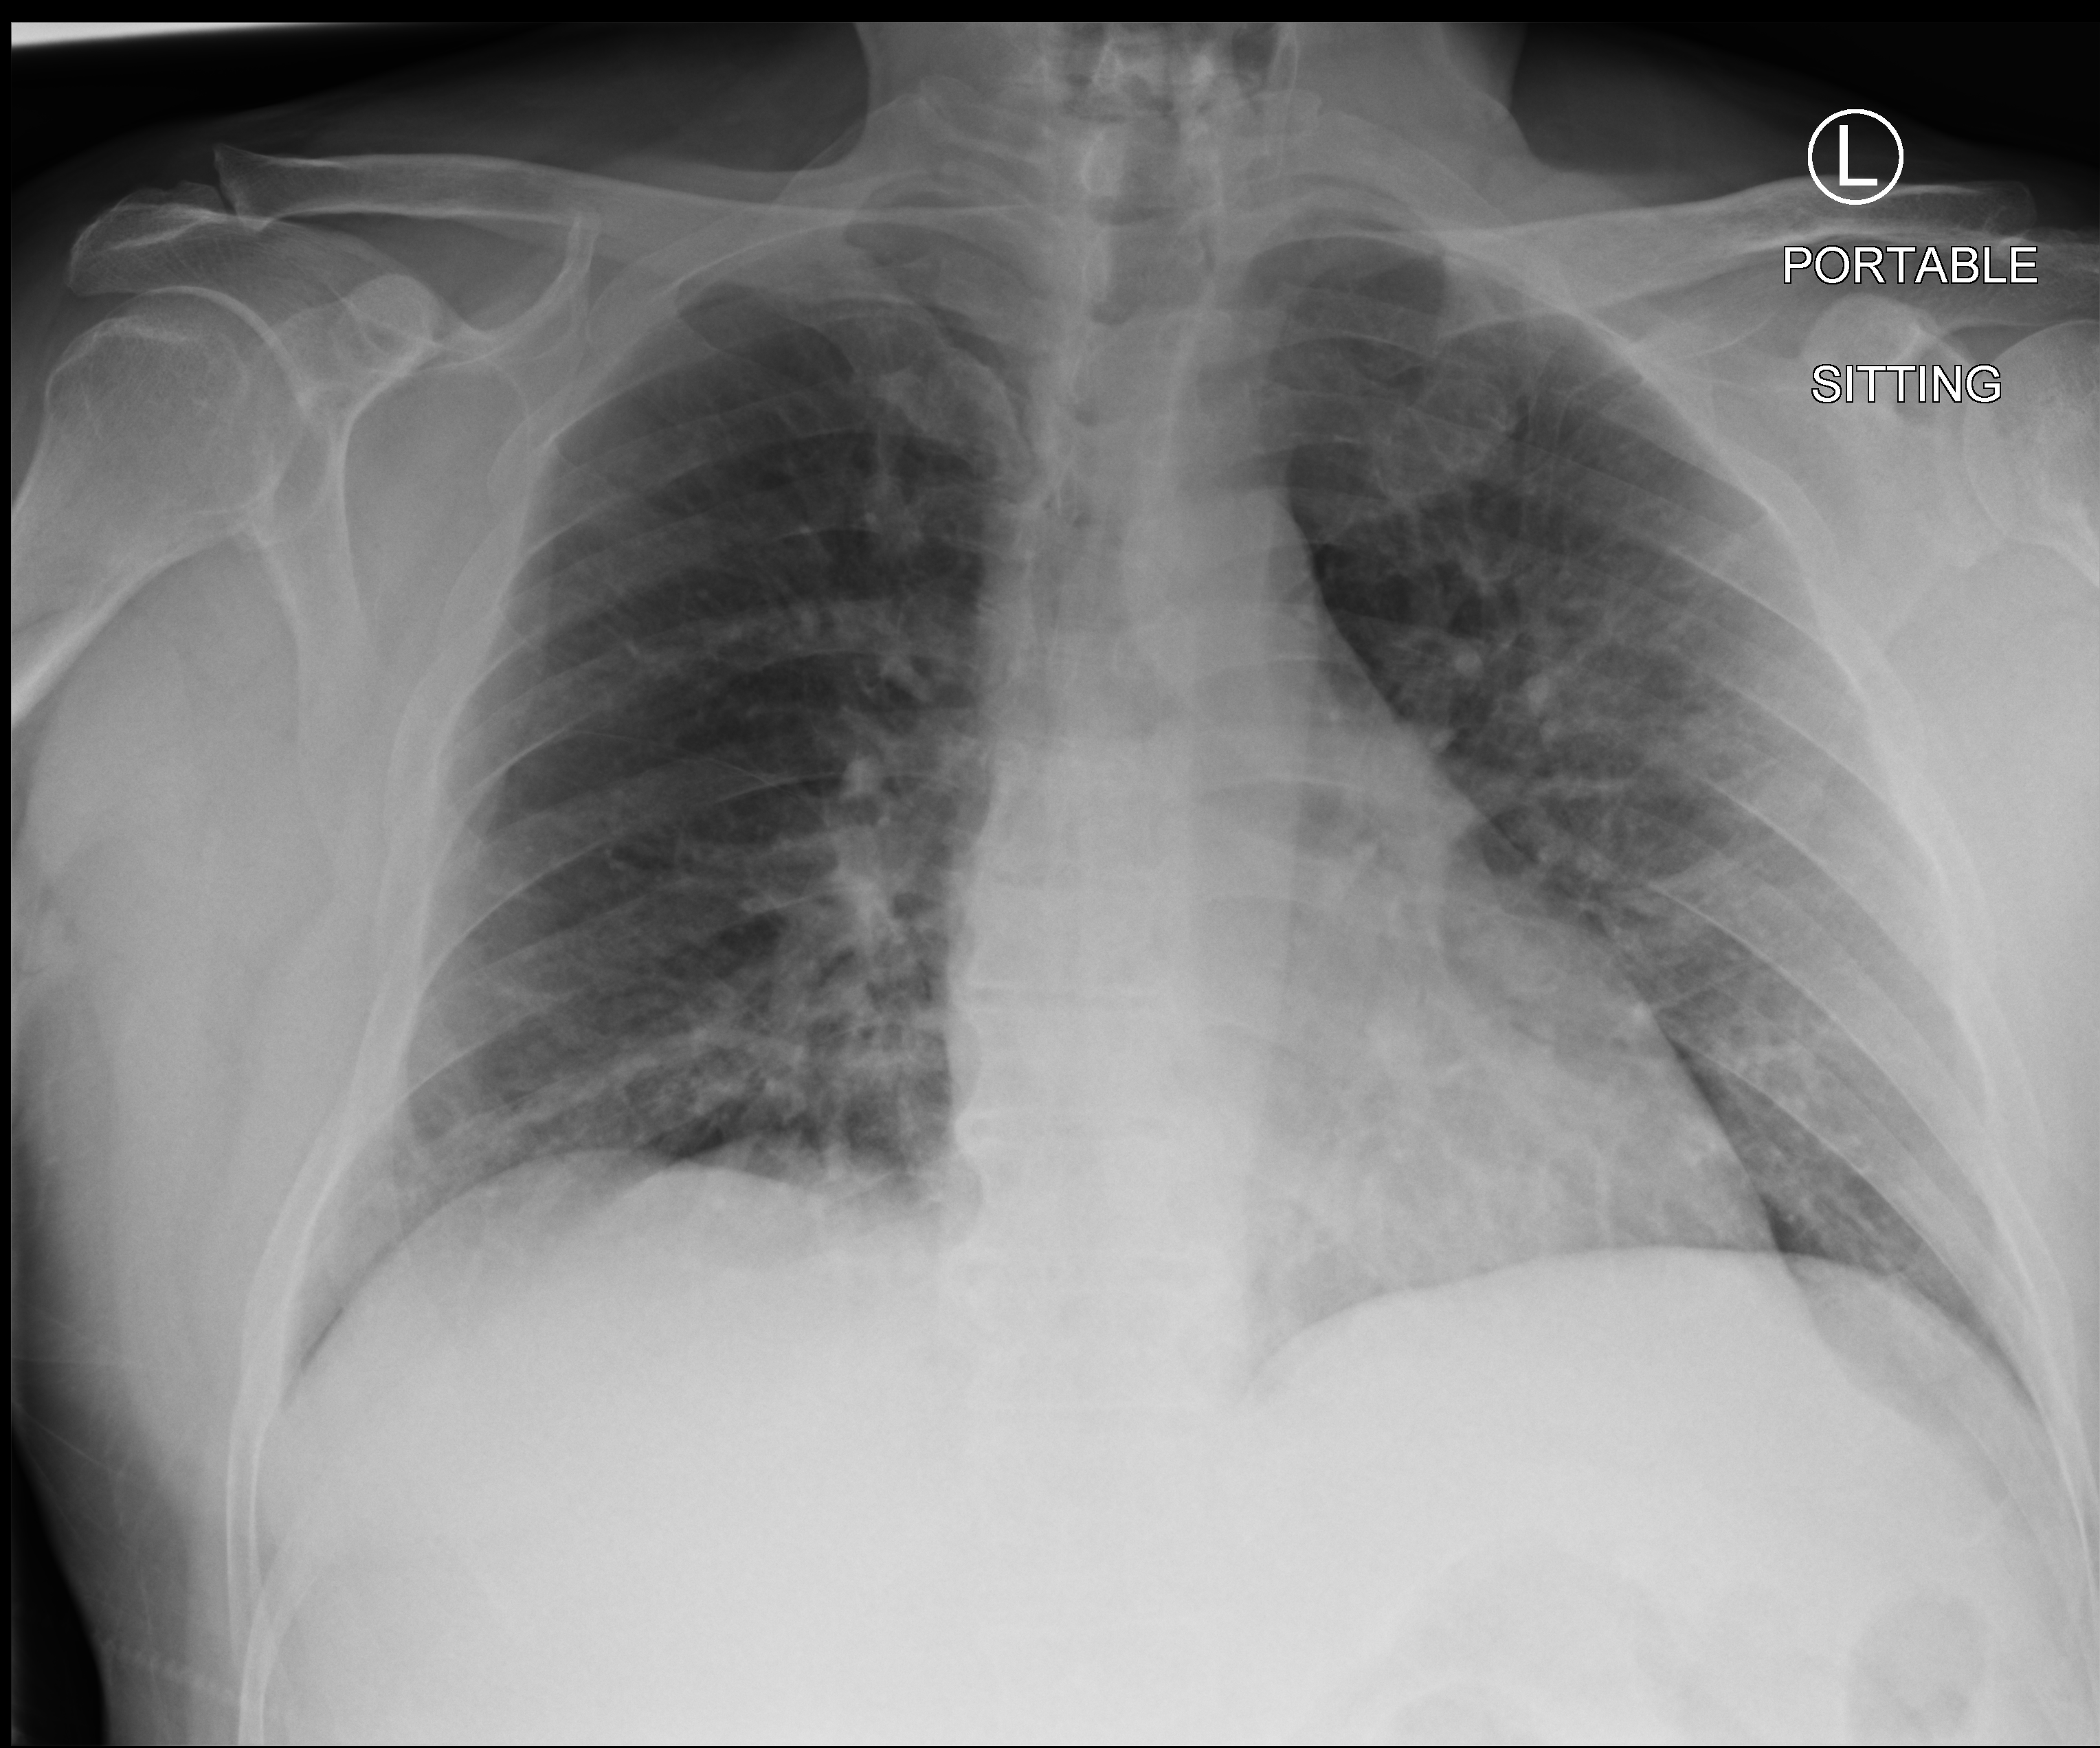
Frontal chest film.
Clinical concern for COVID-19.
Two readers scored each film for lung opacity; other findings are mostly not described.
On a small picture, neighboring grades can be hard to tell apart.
Right lung: mixed opacity, mostly ground-glass, involving under 25%. Left lung: mixed opacity, mostly ground-glass, involving 51–75%.